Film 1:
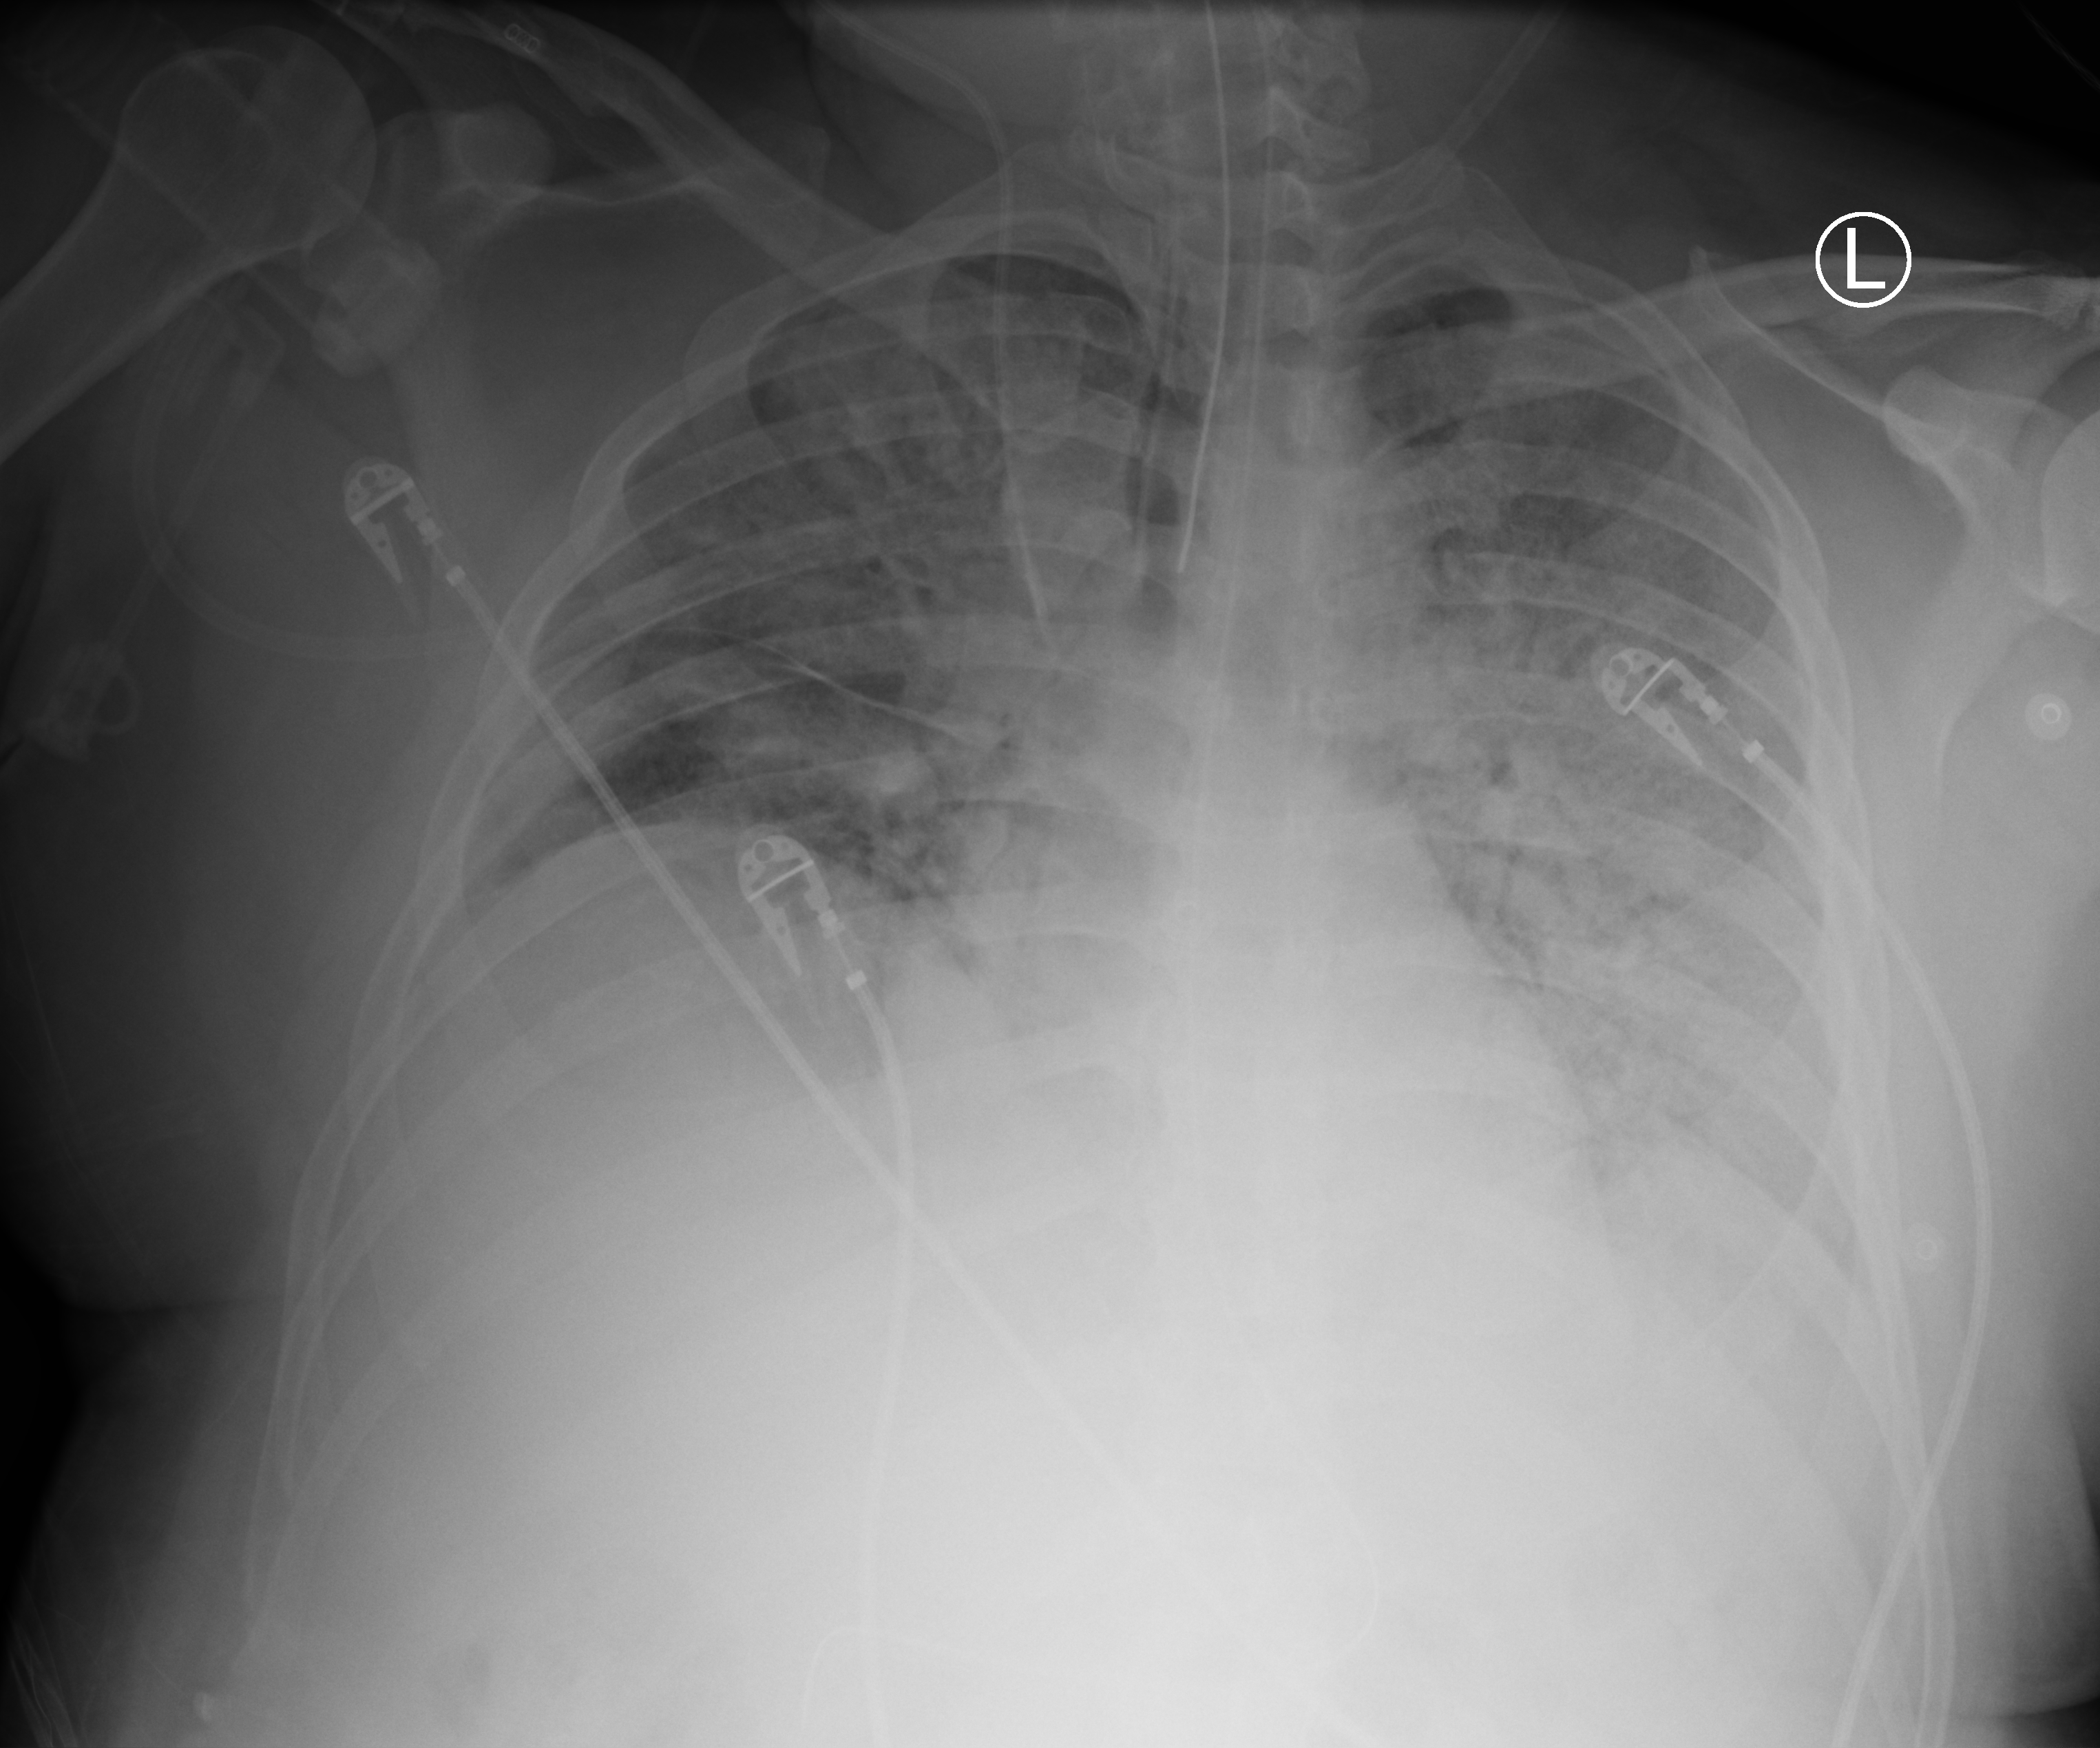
Chest X-ray, frontal view.
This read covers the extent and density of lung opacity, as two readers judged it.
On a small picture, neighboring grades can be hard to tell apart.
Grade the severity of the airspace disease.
Right lung: one reader saw the densest grade of opacity (grade 4, white-out), involving over 75%; the other saw mixed opacity, mostly consolidation, involving over 75%. Left lung: one reader saw the densest grade of opacity (grade 4, white-out), involving over 75%; the other saw mixed opacity, mostly consolidation, involving over 75%.
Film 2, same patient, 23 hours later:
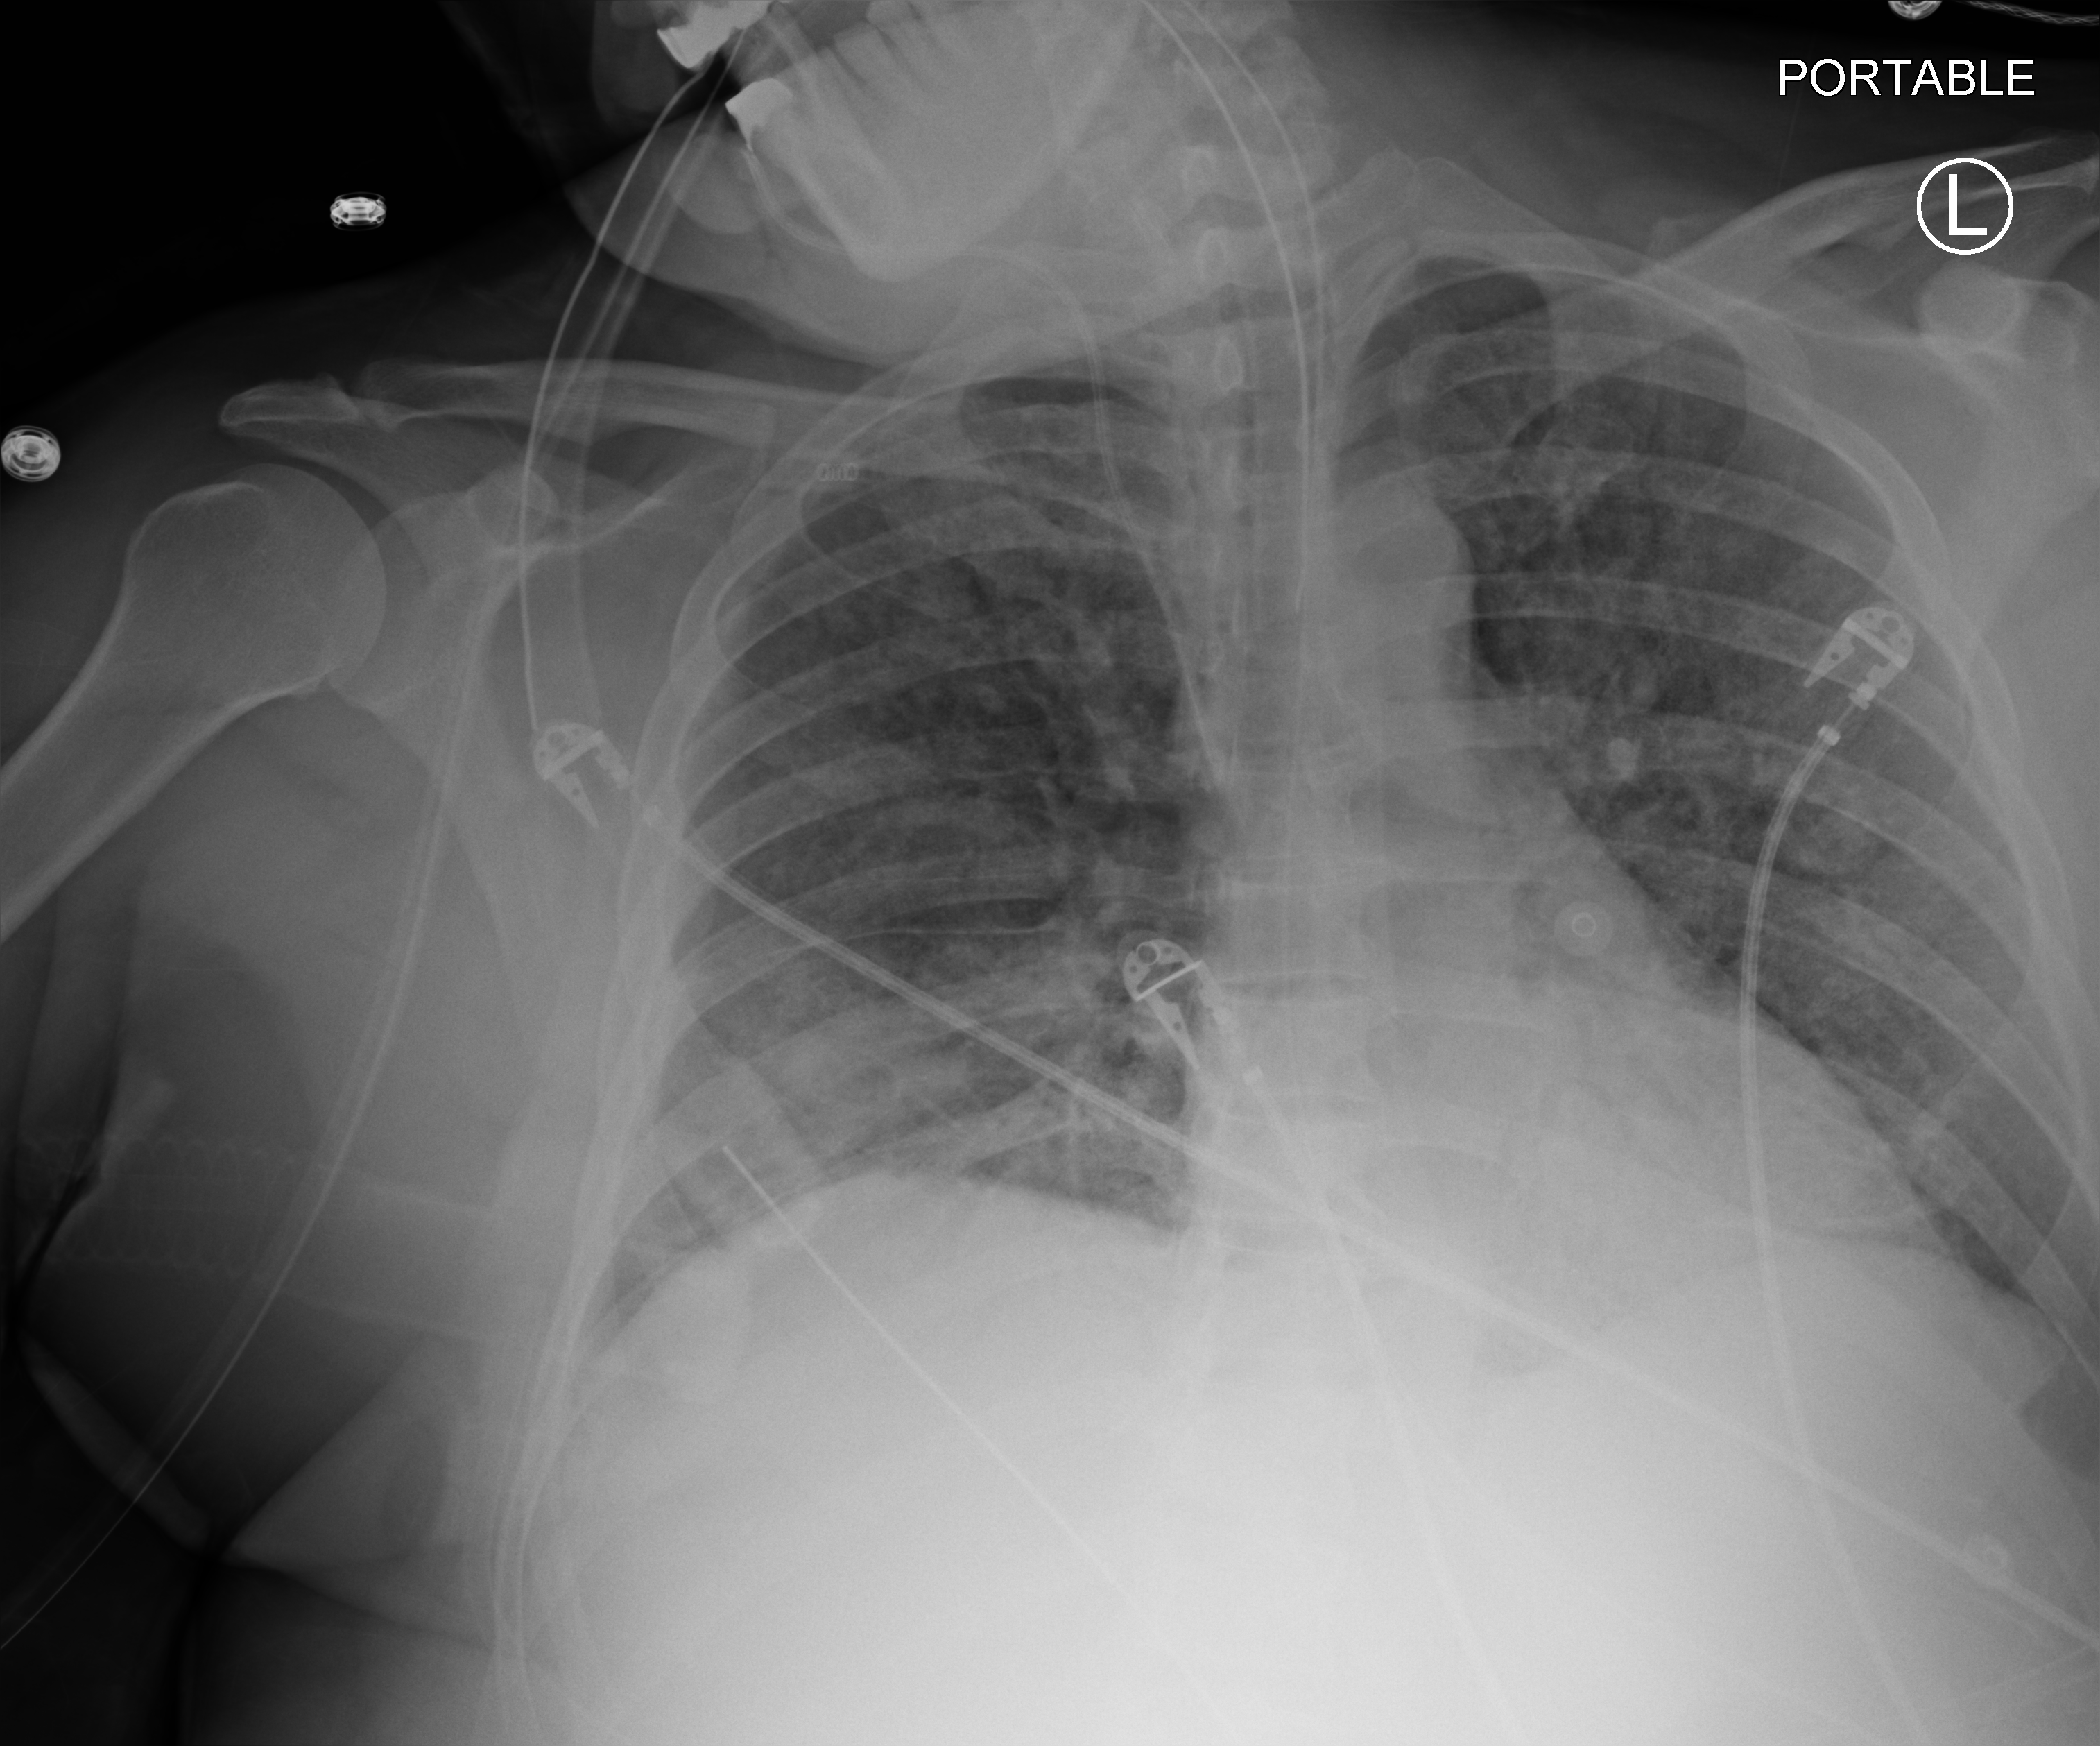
Right lung: one reader saw mixed opacity, mostly consolidation, involving over 75%; the other saw mixed opacity, mostly ground-glass, involving over 75%. Left lung: mixed opacity, mostly ground-glass, involving over 75%.
The first and last films have the same mean total extent, 8 of 8.